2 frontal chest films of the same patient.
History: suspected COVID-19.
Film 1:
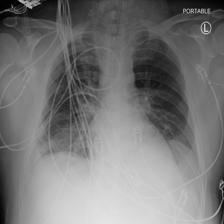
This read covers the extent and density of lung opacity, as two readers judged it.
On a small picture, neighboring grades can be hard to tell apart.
Right lung: mixed opacity, mostly ground-glass, involving 25–75% (readers differ). Left lung: one reader saw ground-glass opacity, involving 25–50%; the other saw mixed opacity, mostly ground-glass, involving 25–50%.
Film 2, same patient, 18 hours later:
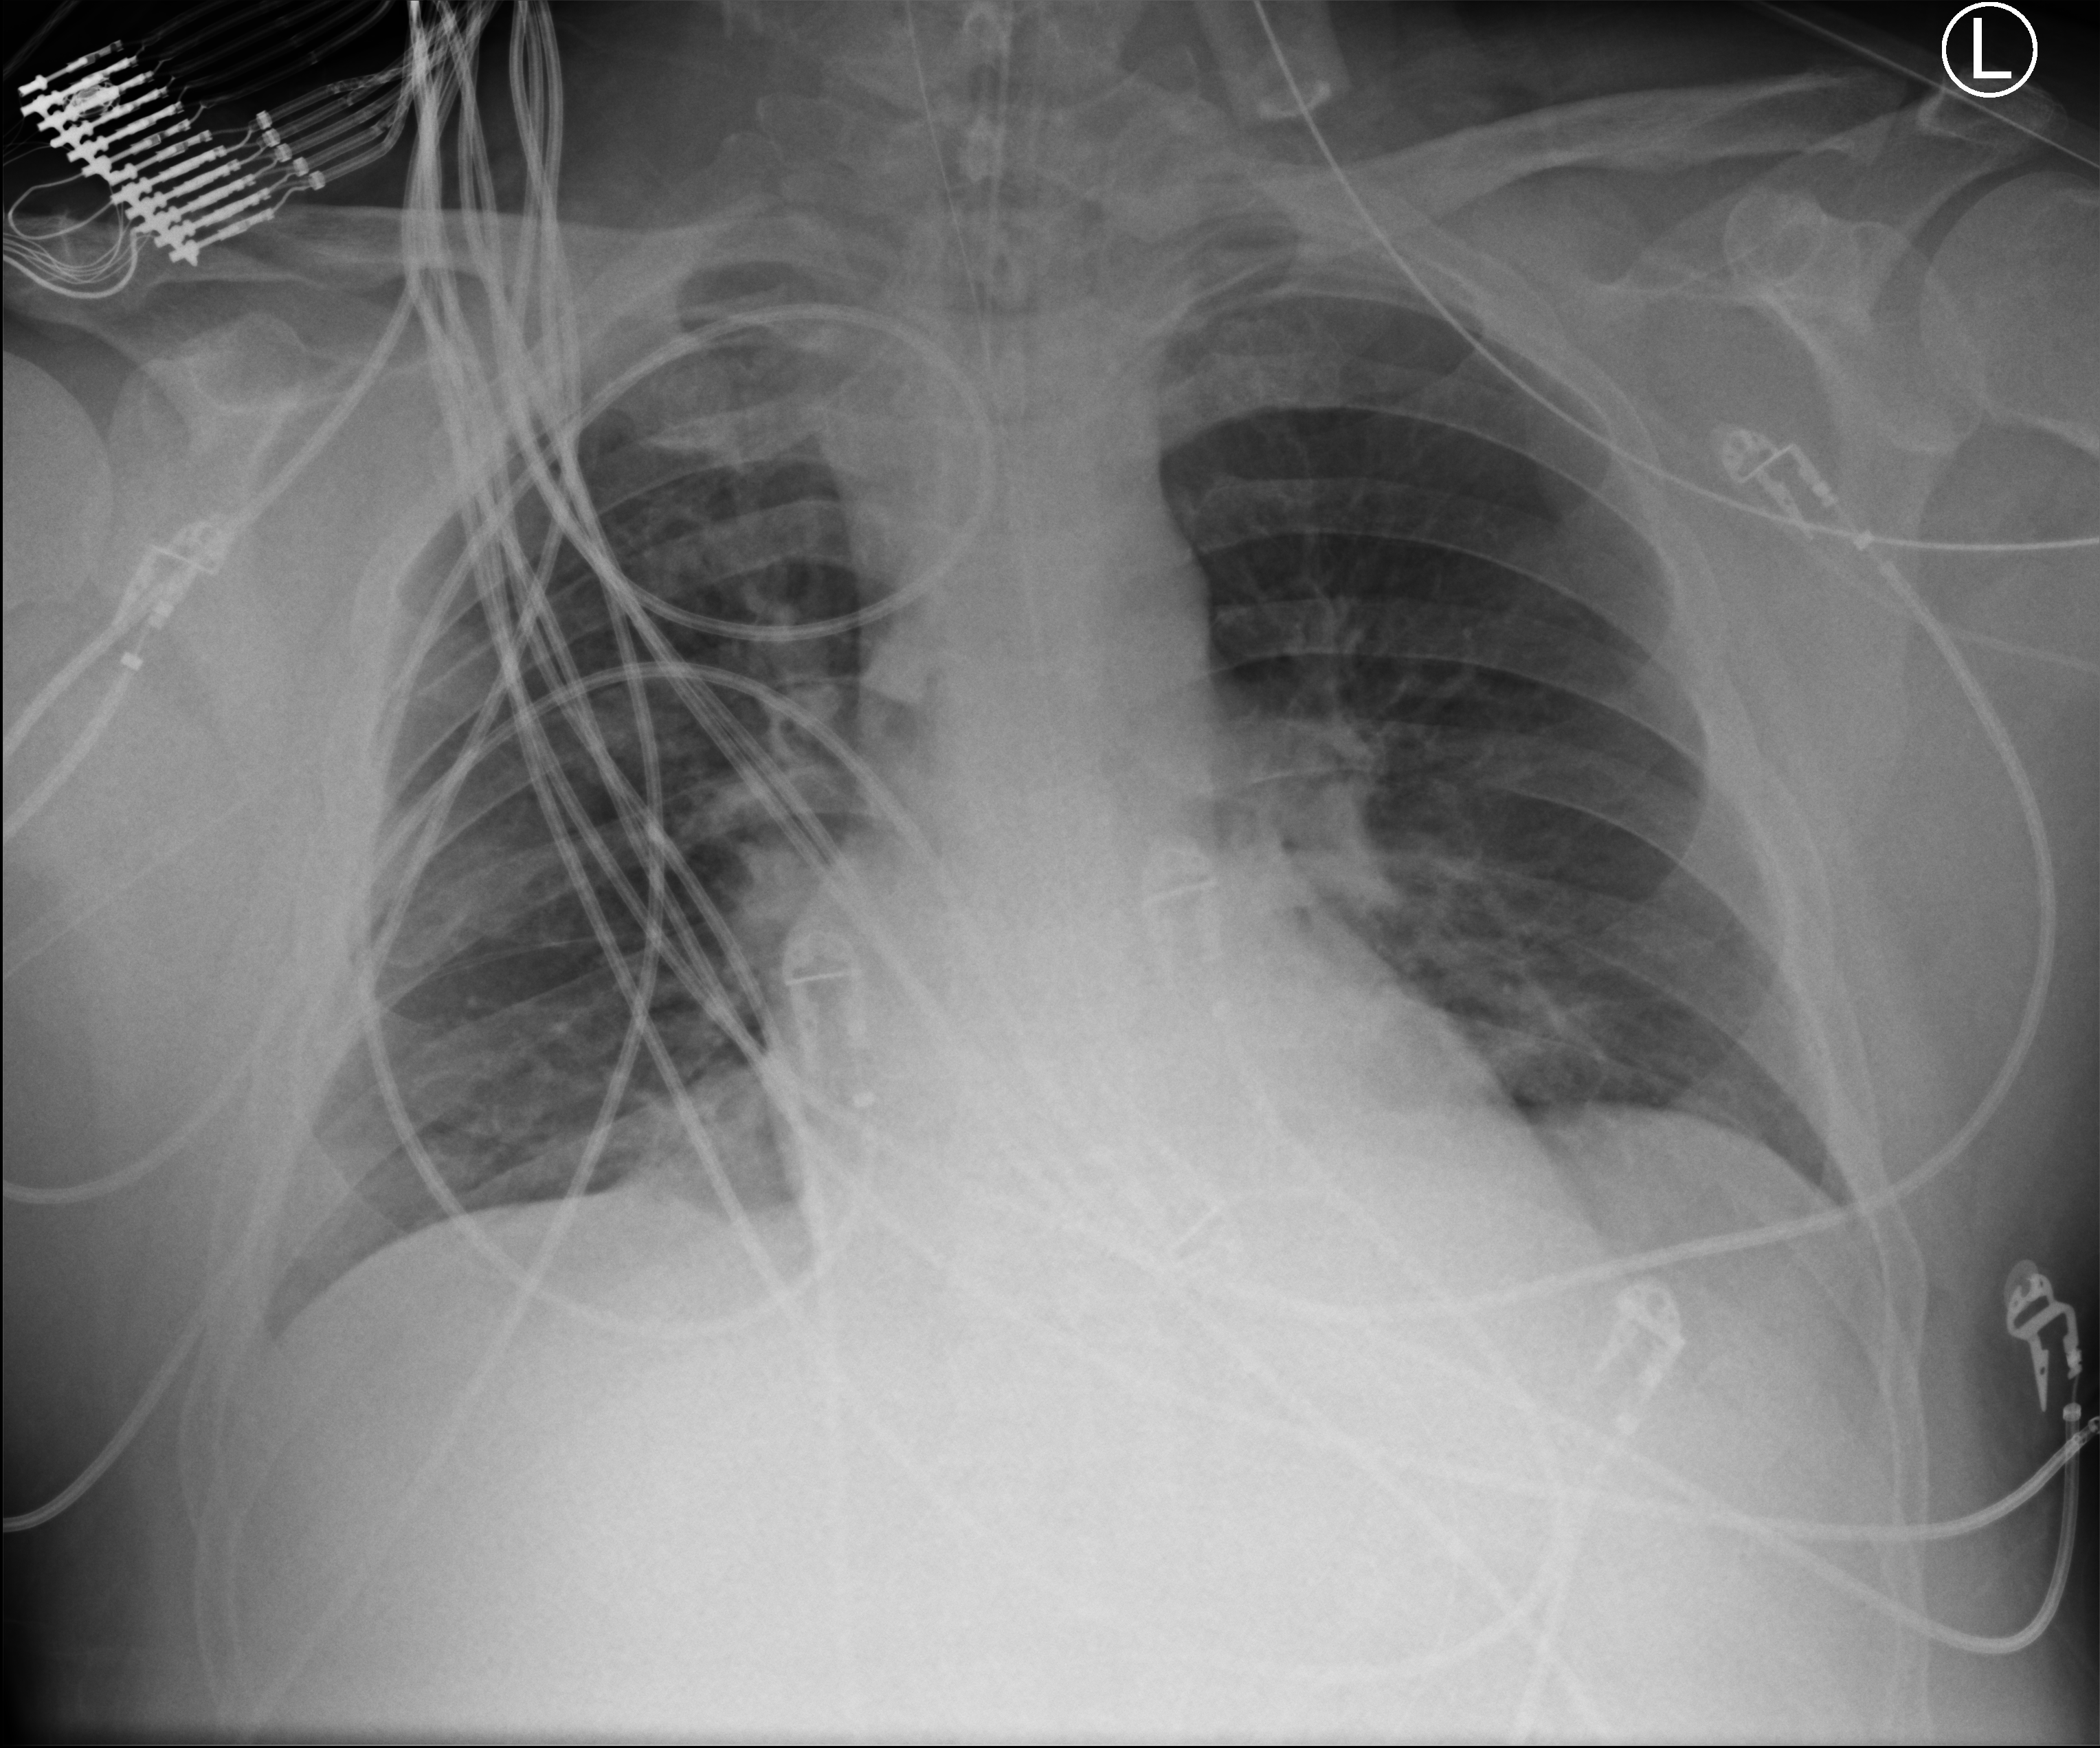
Right lung: one reader saw ground-glass opacity, involving under 25%; the other saw mixed opacity, mostly ground-glass, involving under 25%. Left lung: mixed opacity, mostly ground-glass, involving under 25%.
From the first film to the last, mean total extent fell from 4.5 to 2 of 8.